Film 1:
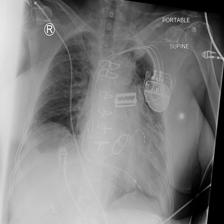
Frontal chest radiograph.
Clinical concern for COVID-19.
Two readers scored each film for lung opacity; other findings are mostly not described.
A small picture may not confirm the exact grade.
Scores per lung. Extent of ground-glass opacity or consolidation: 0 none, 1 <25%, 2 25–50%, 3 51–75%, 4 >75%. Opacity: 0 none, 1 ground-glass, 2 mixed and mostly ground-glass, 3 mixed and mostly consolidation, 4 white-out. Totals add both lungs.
{"reads": [{"right_extent": 1, "right_opacity": 1, "left_extent": 2, "left_opacity": 2}, {"right_extent": 2, "right_opacity": 1, "left_extent": 2, "left_opacity": 1}]}
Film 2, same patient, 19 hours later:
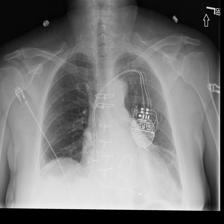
{"reads": [{"right_extent": 1, "right_opacity": 1, "left_extent": 1, "left_opacity": 1}, {"right_extent": 0, "right_opacity": 0, "left_extent": 1, "left_opacity": 1}]}
Mean total extent fell from 3.5 of 8 on the first film to 1.5 on the last.